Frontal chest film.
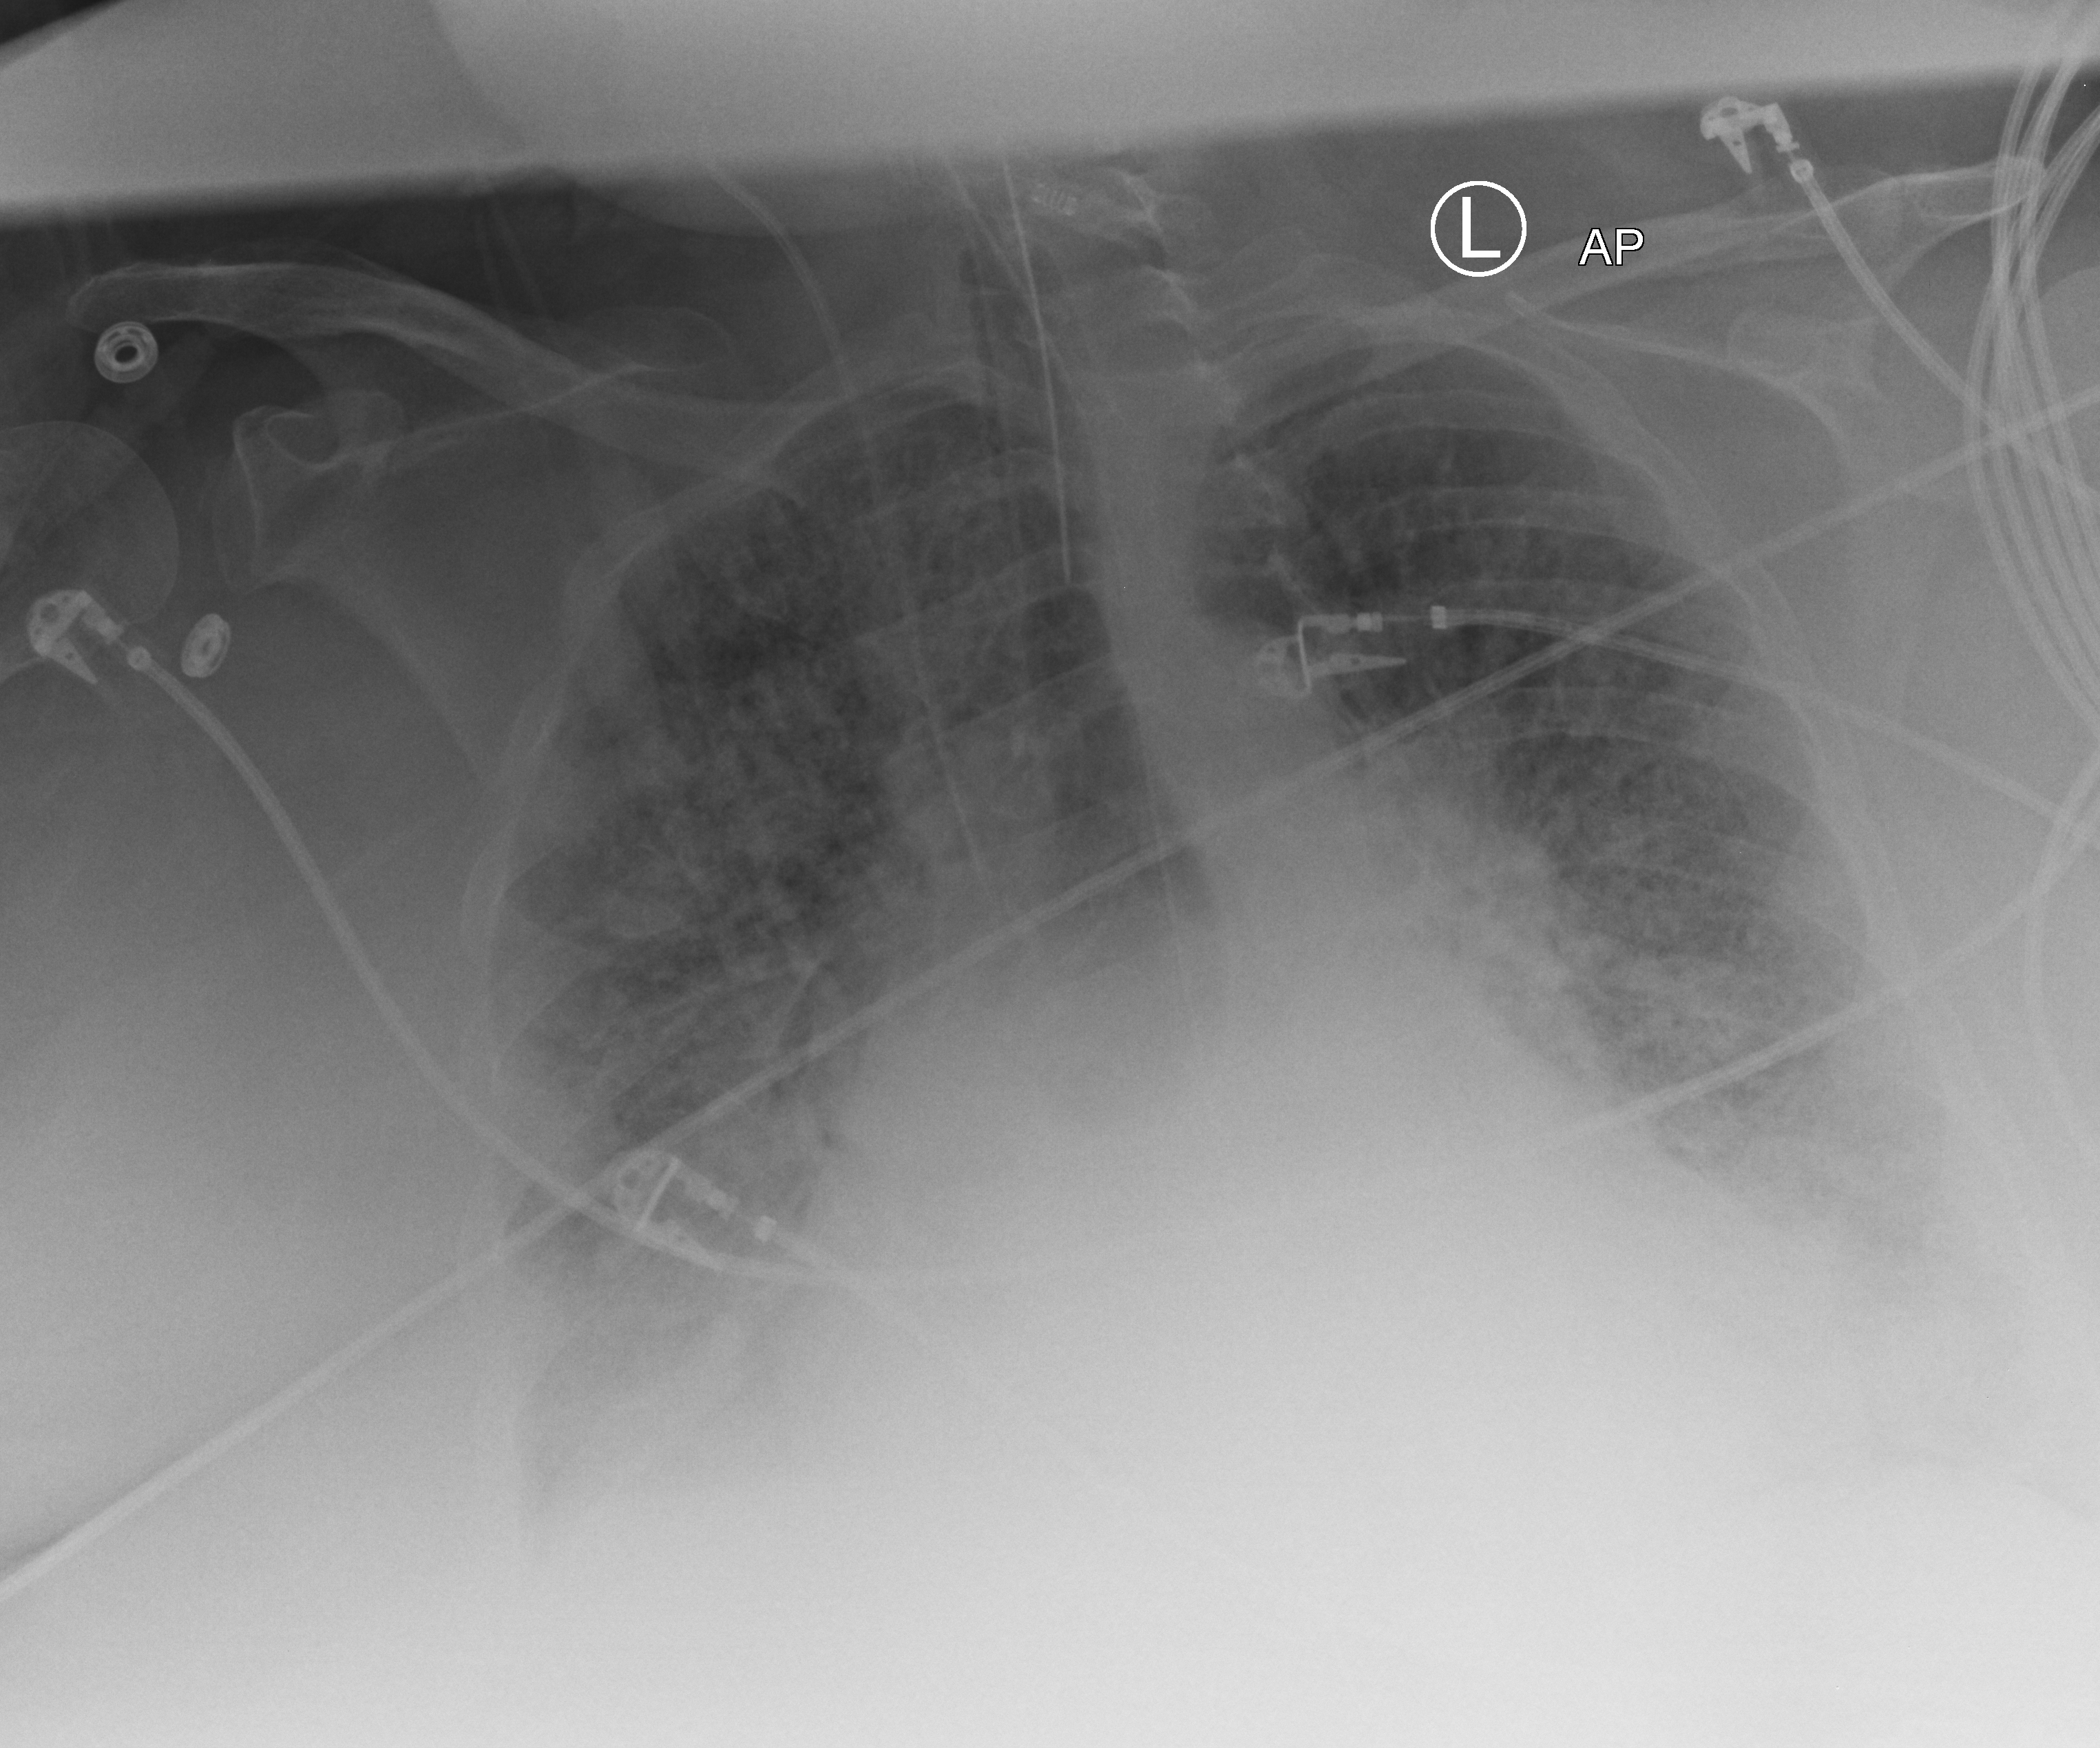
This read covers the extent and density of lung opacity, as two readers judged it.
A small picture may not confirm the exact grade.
Right lung: mixed opacity, mostly ground-glass, involving over 75%. Left lung: mixed opacity, mostly ground-glass, involving 51–100% (readers differ).